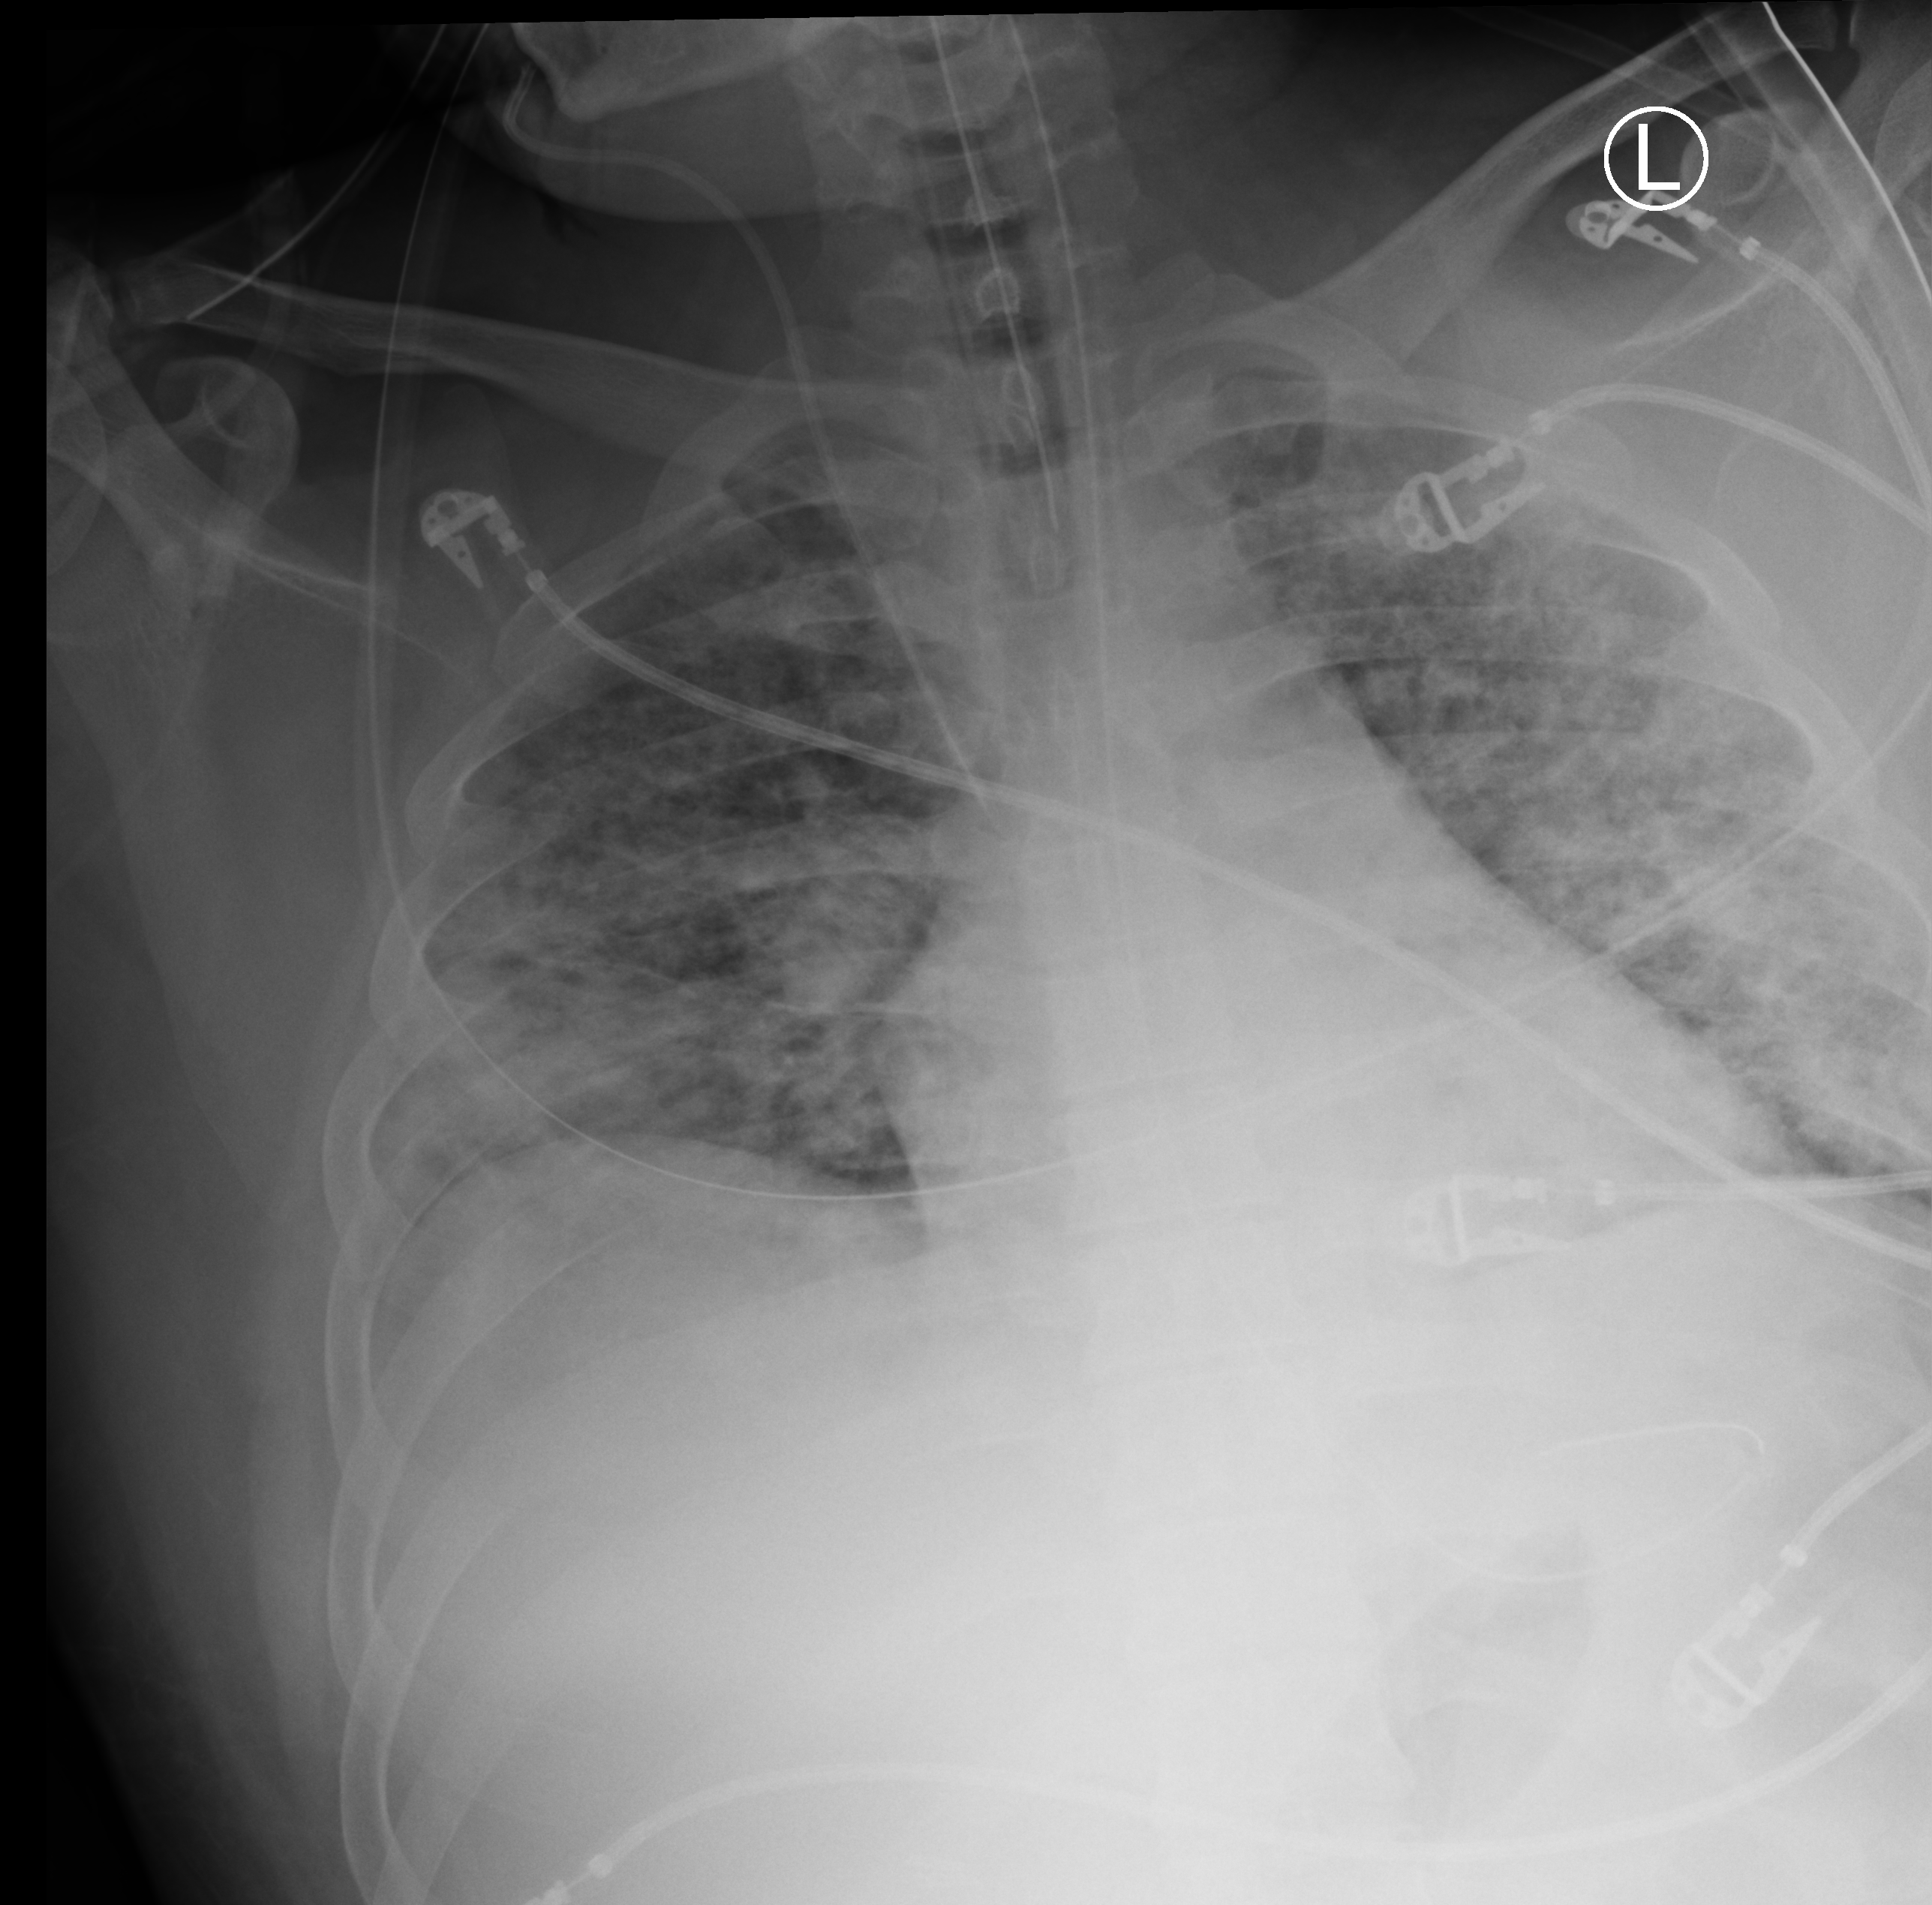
Frontal chest film.
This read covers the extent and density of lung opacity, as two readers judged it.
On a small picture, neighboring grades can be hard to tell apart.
Right lung: mixed opacity, mostly consolidation, involving over 75%. Left lung: one reader saw the densest grade of opacity (grade 4, white-out), involving over 75%; the other saw mixed opacity, mostly consolidation, involving over 75%.